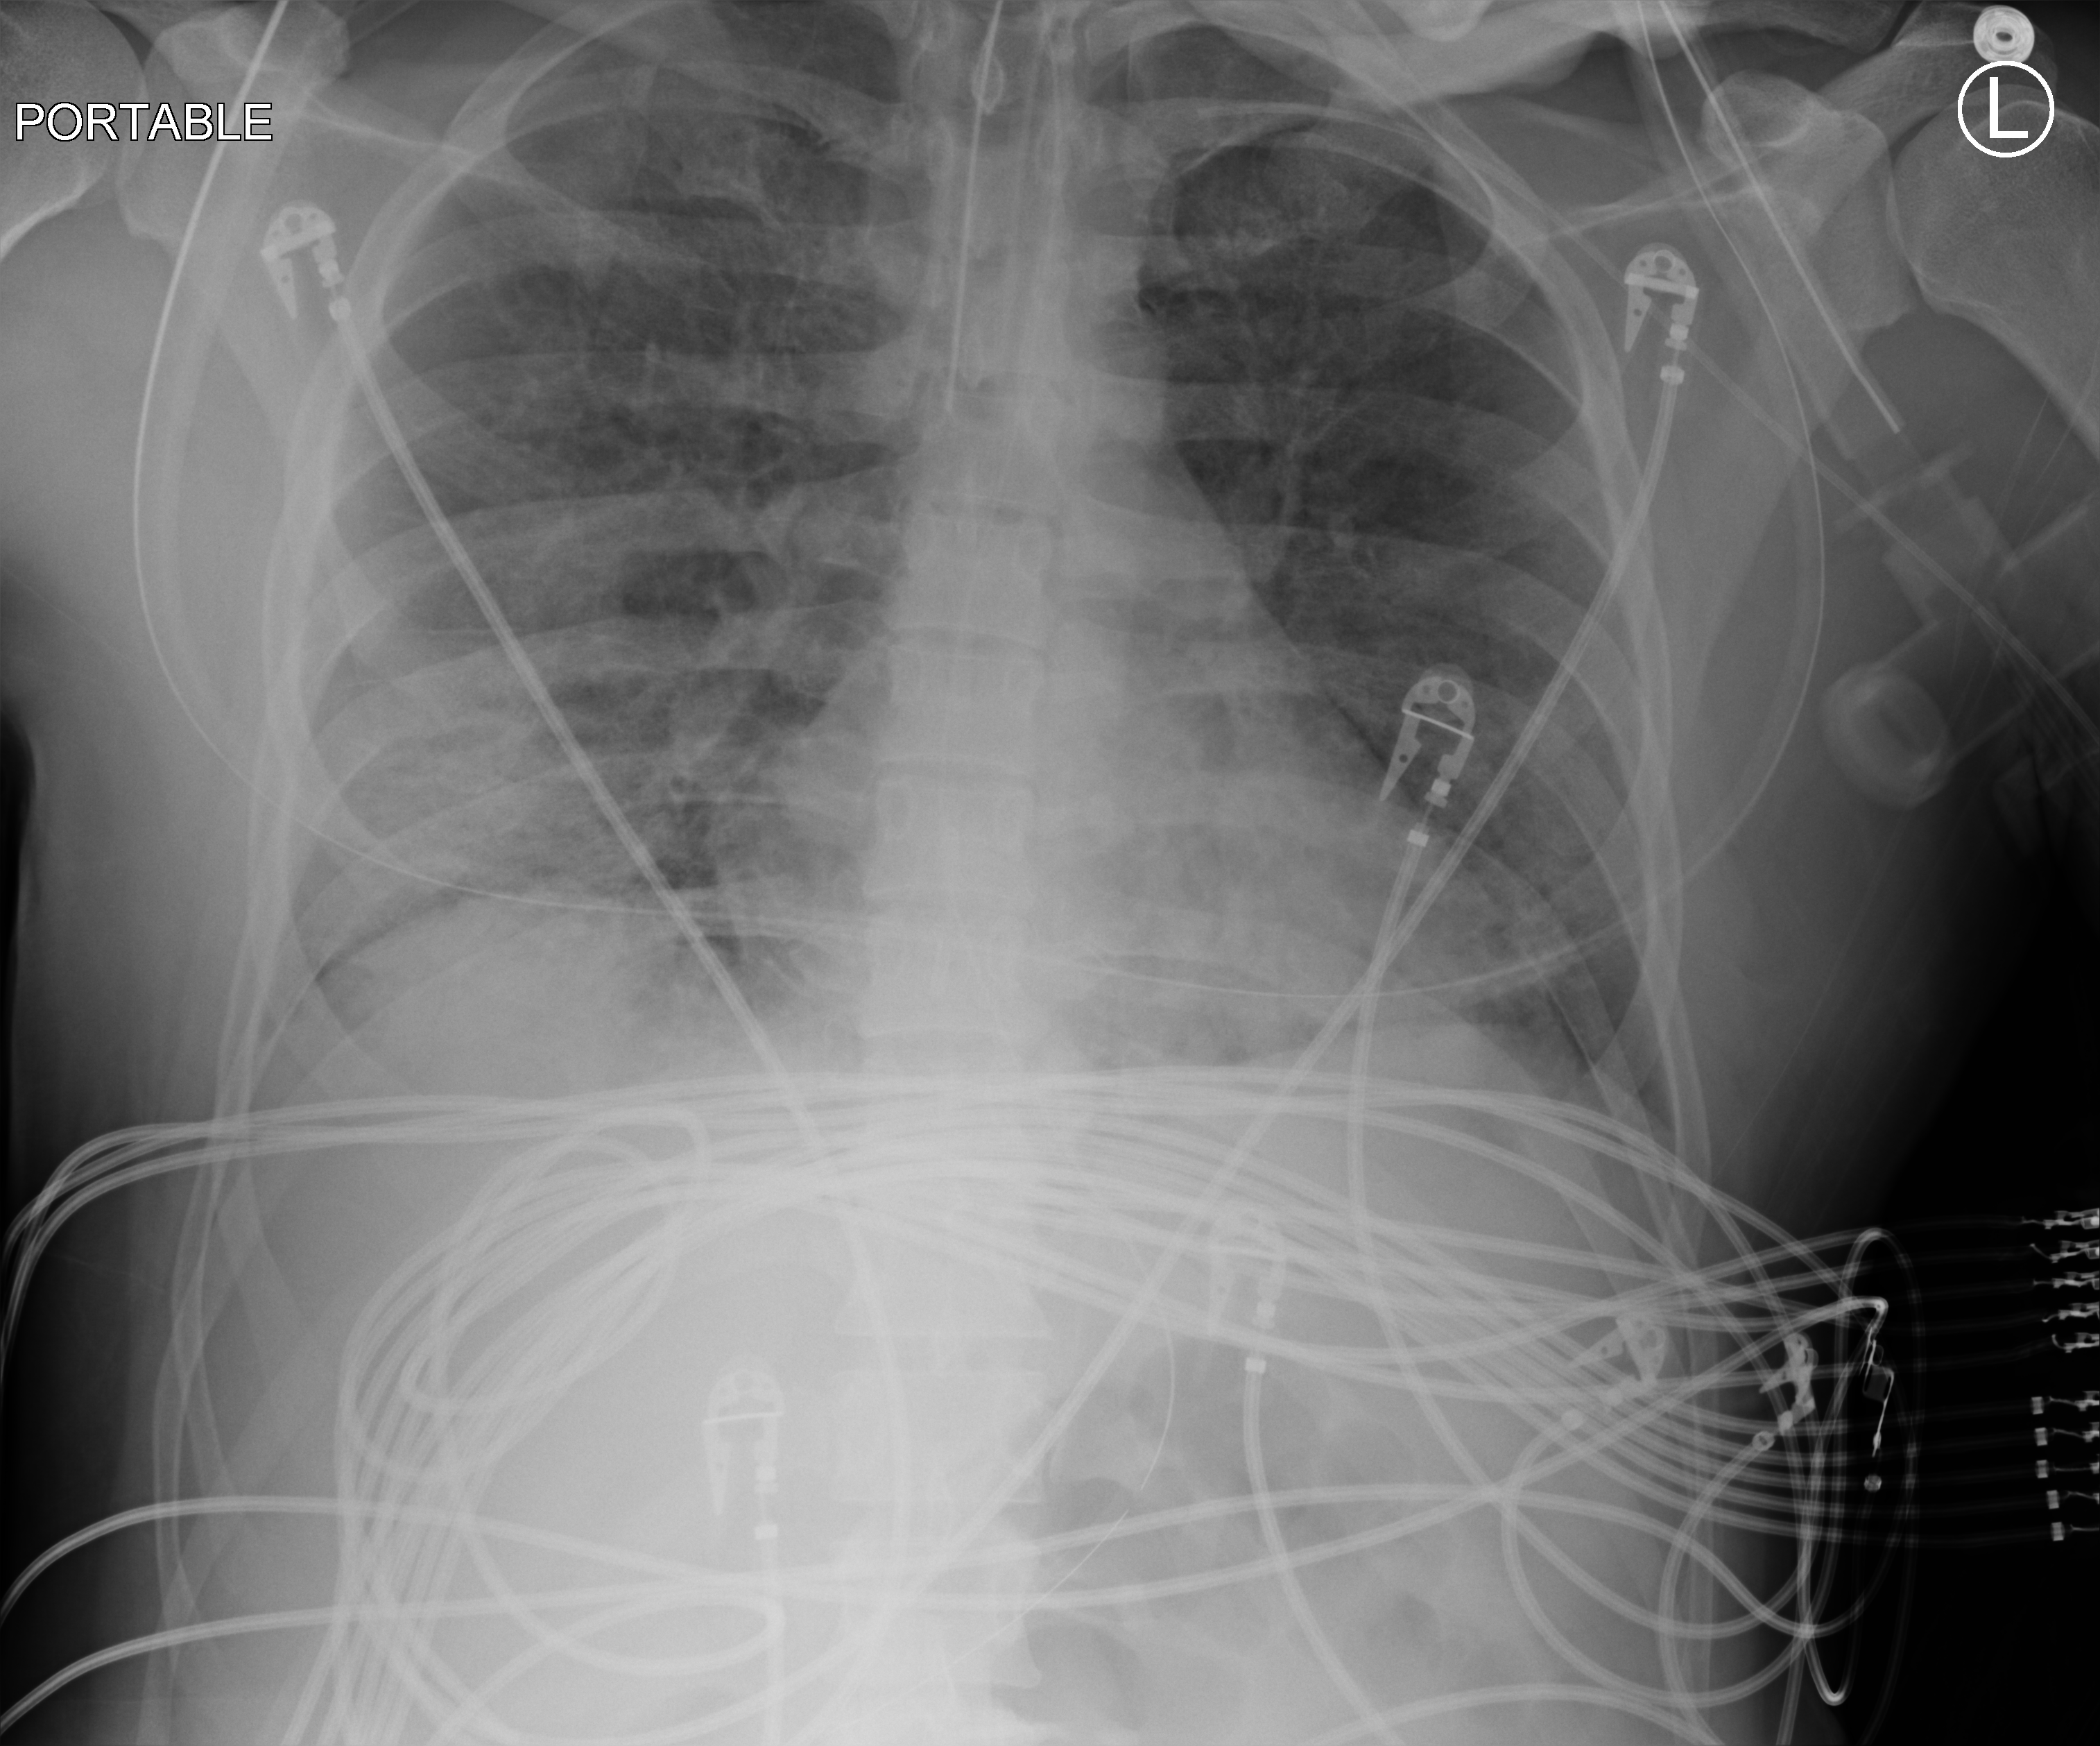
Chest X-ray, frontal view.
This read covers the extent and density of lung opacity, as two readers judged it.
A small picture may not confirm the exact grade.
Right lung: one reader saw mixed opacity, mostly consolidation, involving over 75%; the other saw mixed opacity, mostly ground-glass, involving over 75%. Left lung: mixed opacity, mostly ground-glass, involving over 75%.